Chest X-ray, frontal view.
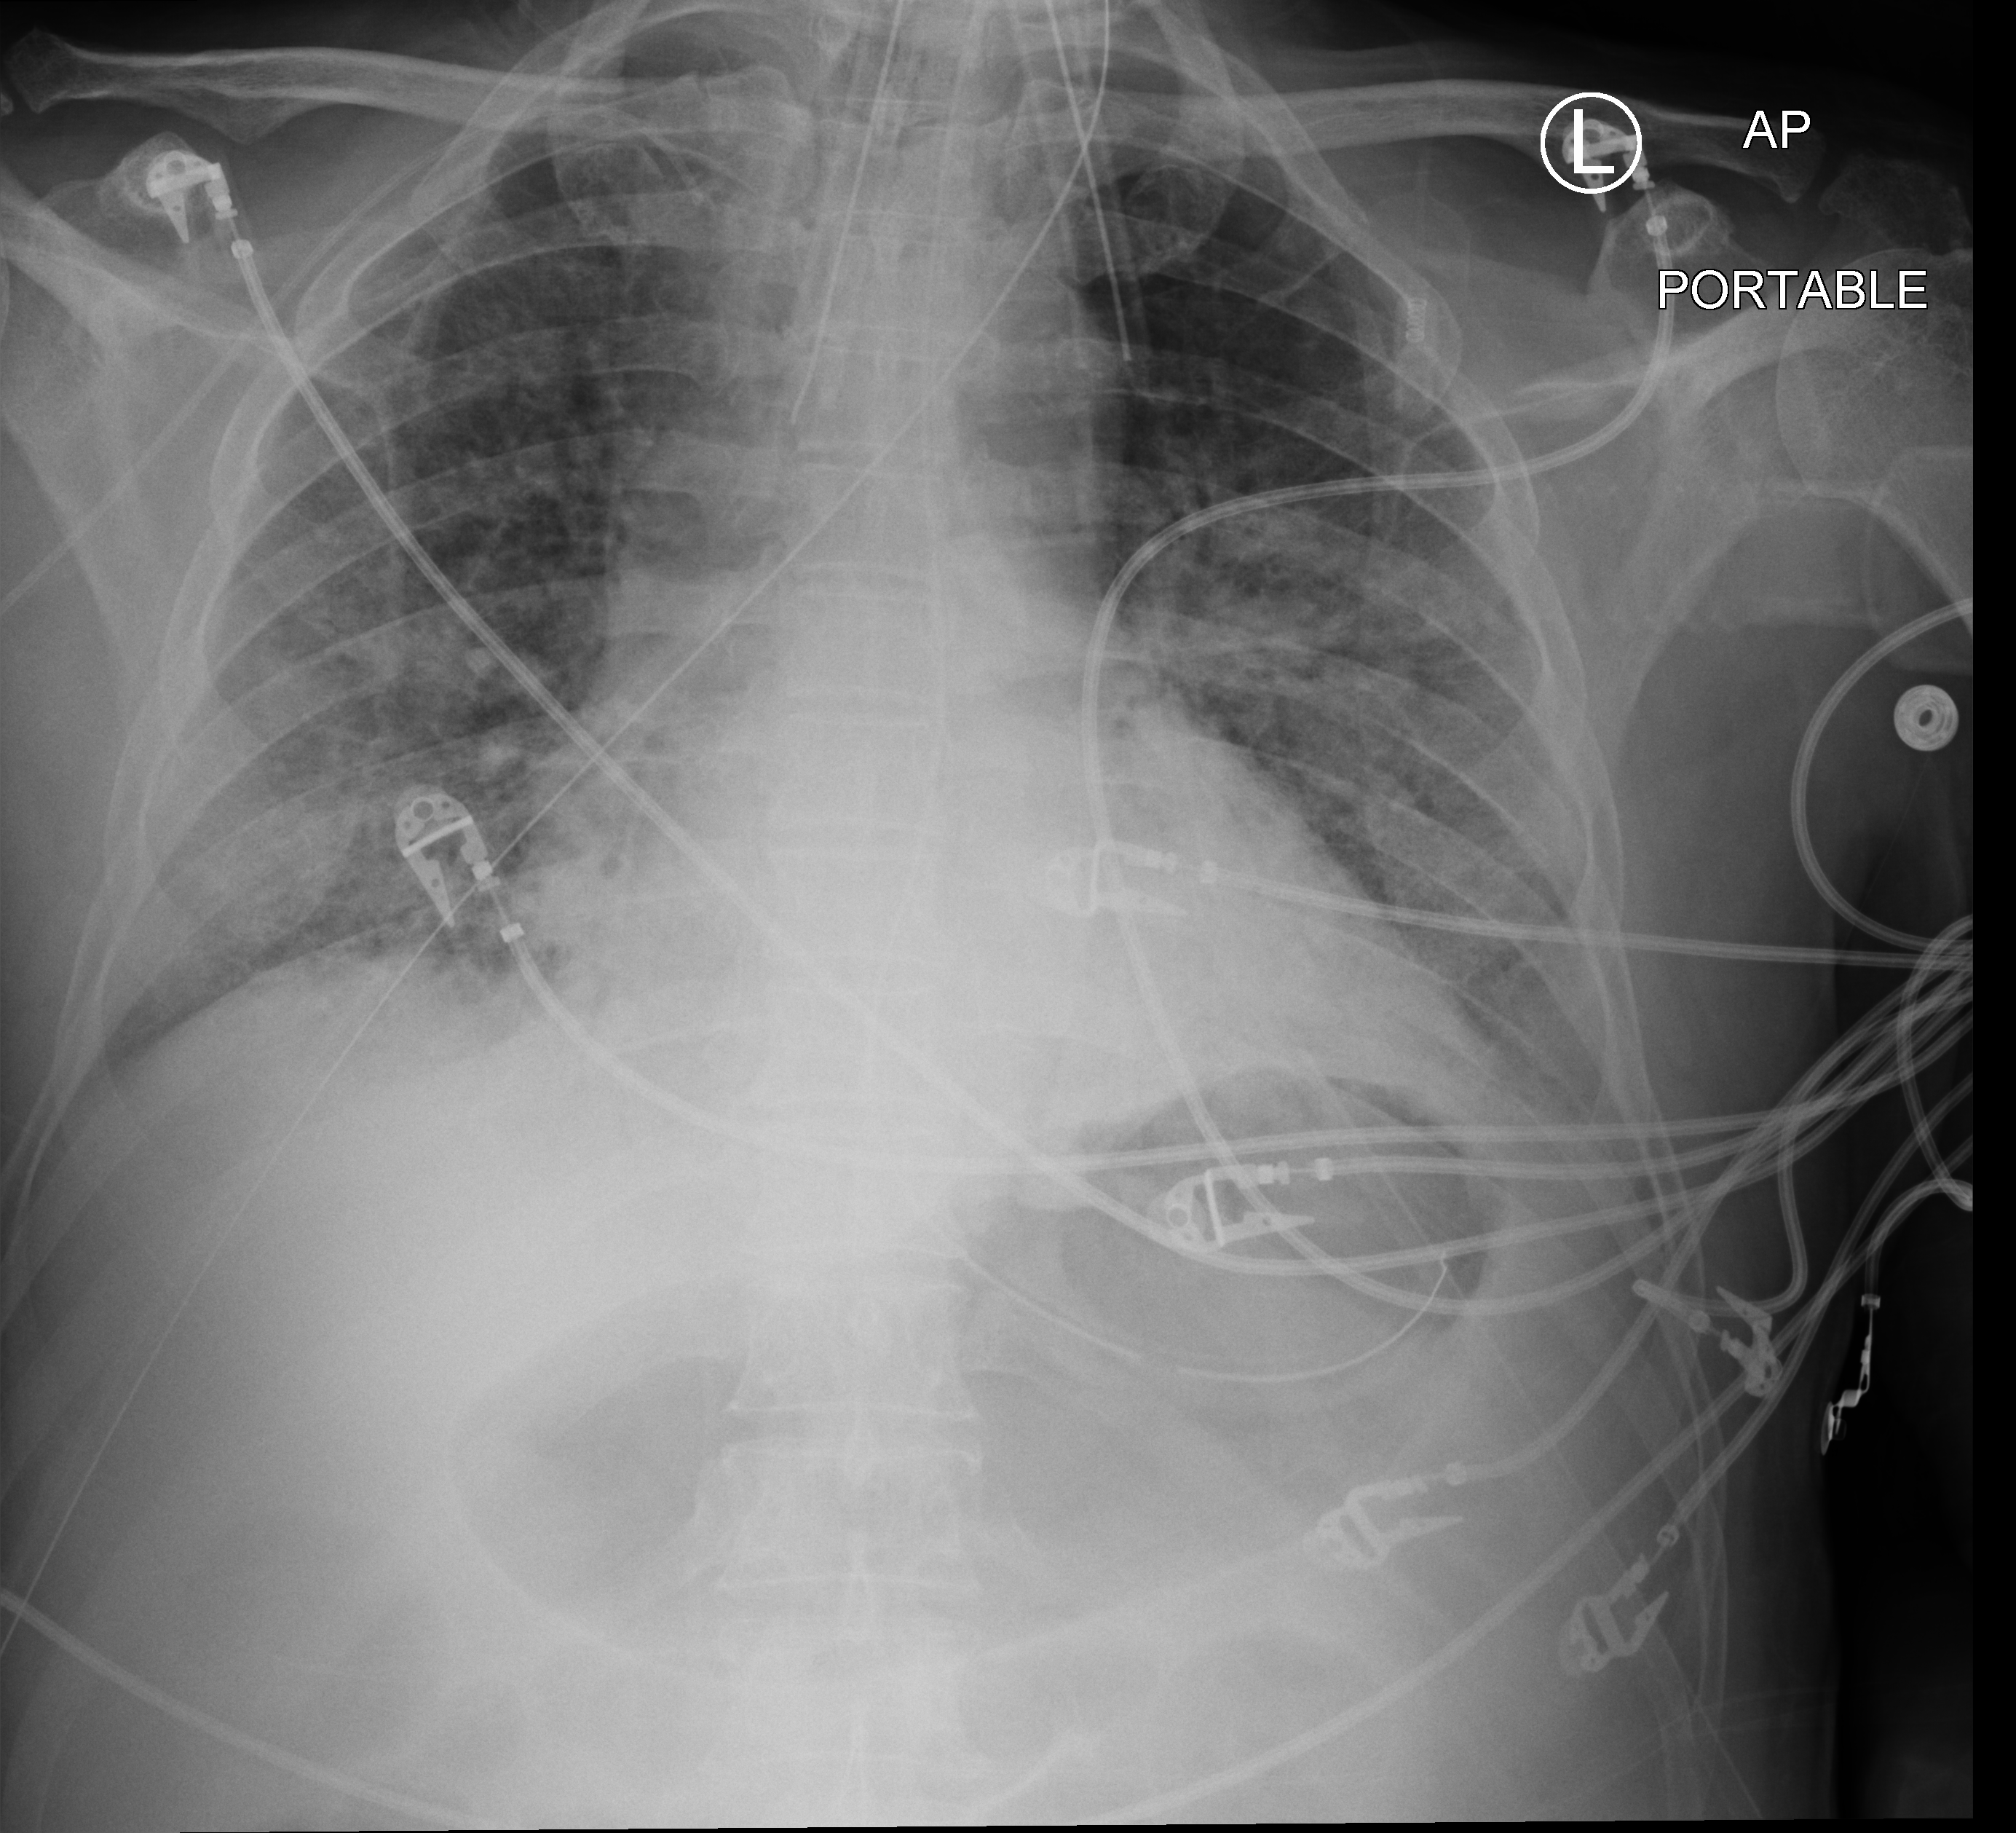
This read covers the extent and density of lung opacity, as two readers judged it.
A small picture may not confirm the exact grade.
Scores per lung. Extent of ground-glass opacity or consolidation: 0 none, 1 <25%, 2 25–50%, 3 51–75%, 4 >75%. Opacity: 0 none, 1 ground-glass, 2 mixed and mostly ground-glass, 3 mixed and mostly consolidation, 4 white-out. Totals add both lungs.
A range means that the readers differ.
Right lung extent 2–3, opacity 2; left lung extent 3, opacity 2–3. Mean totals: extent 5.5 of 8, opacity 4.5 of 8.